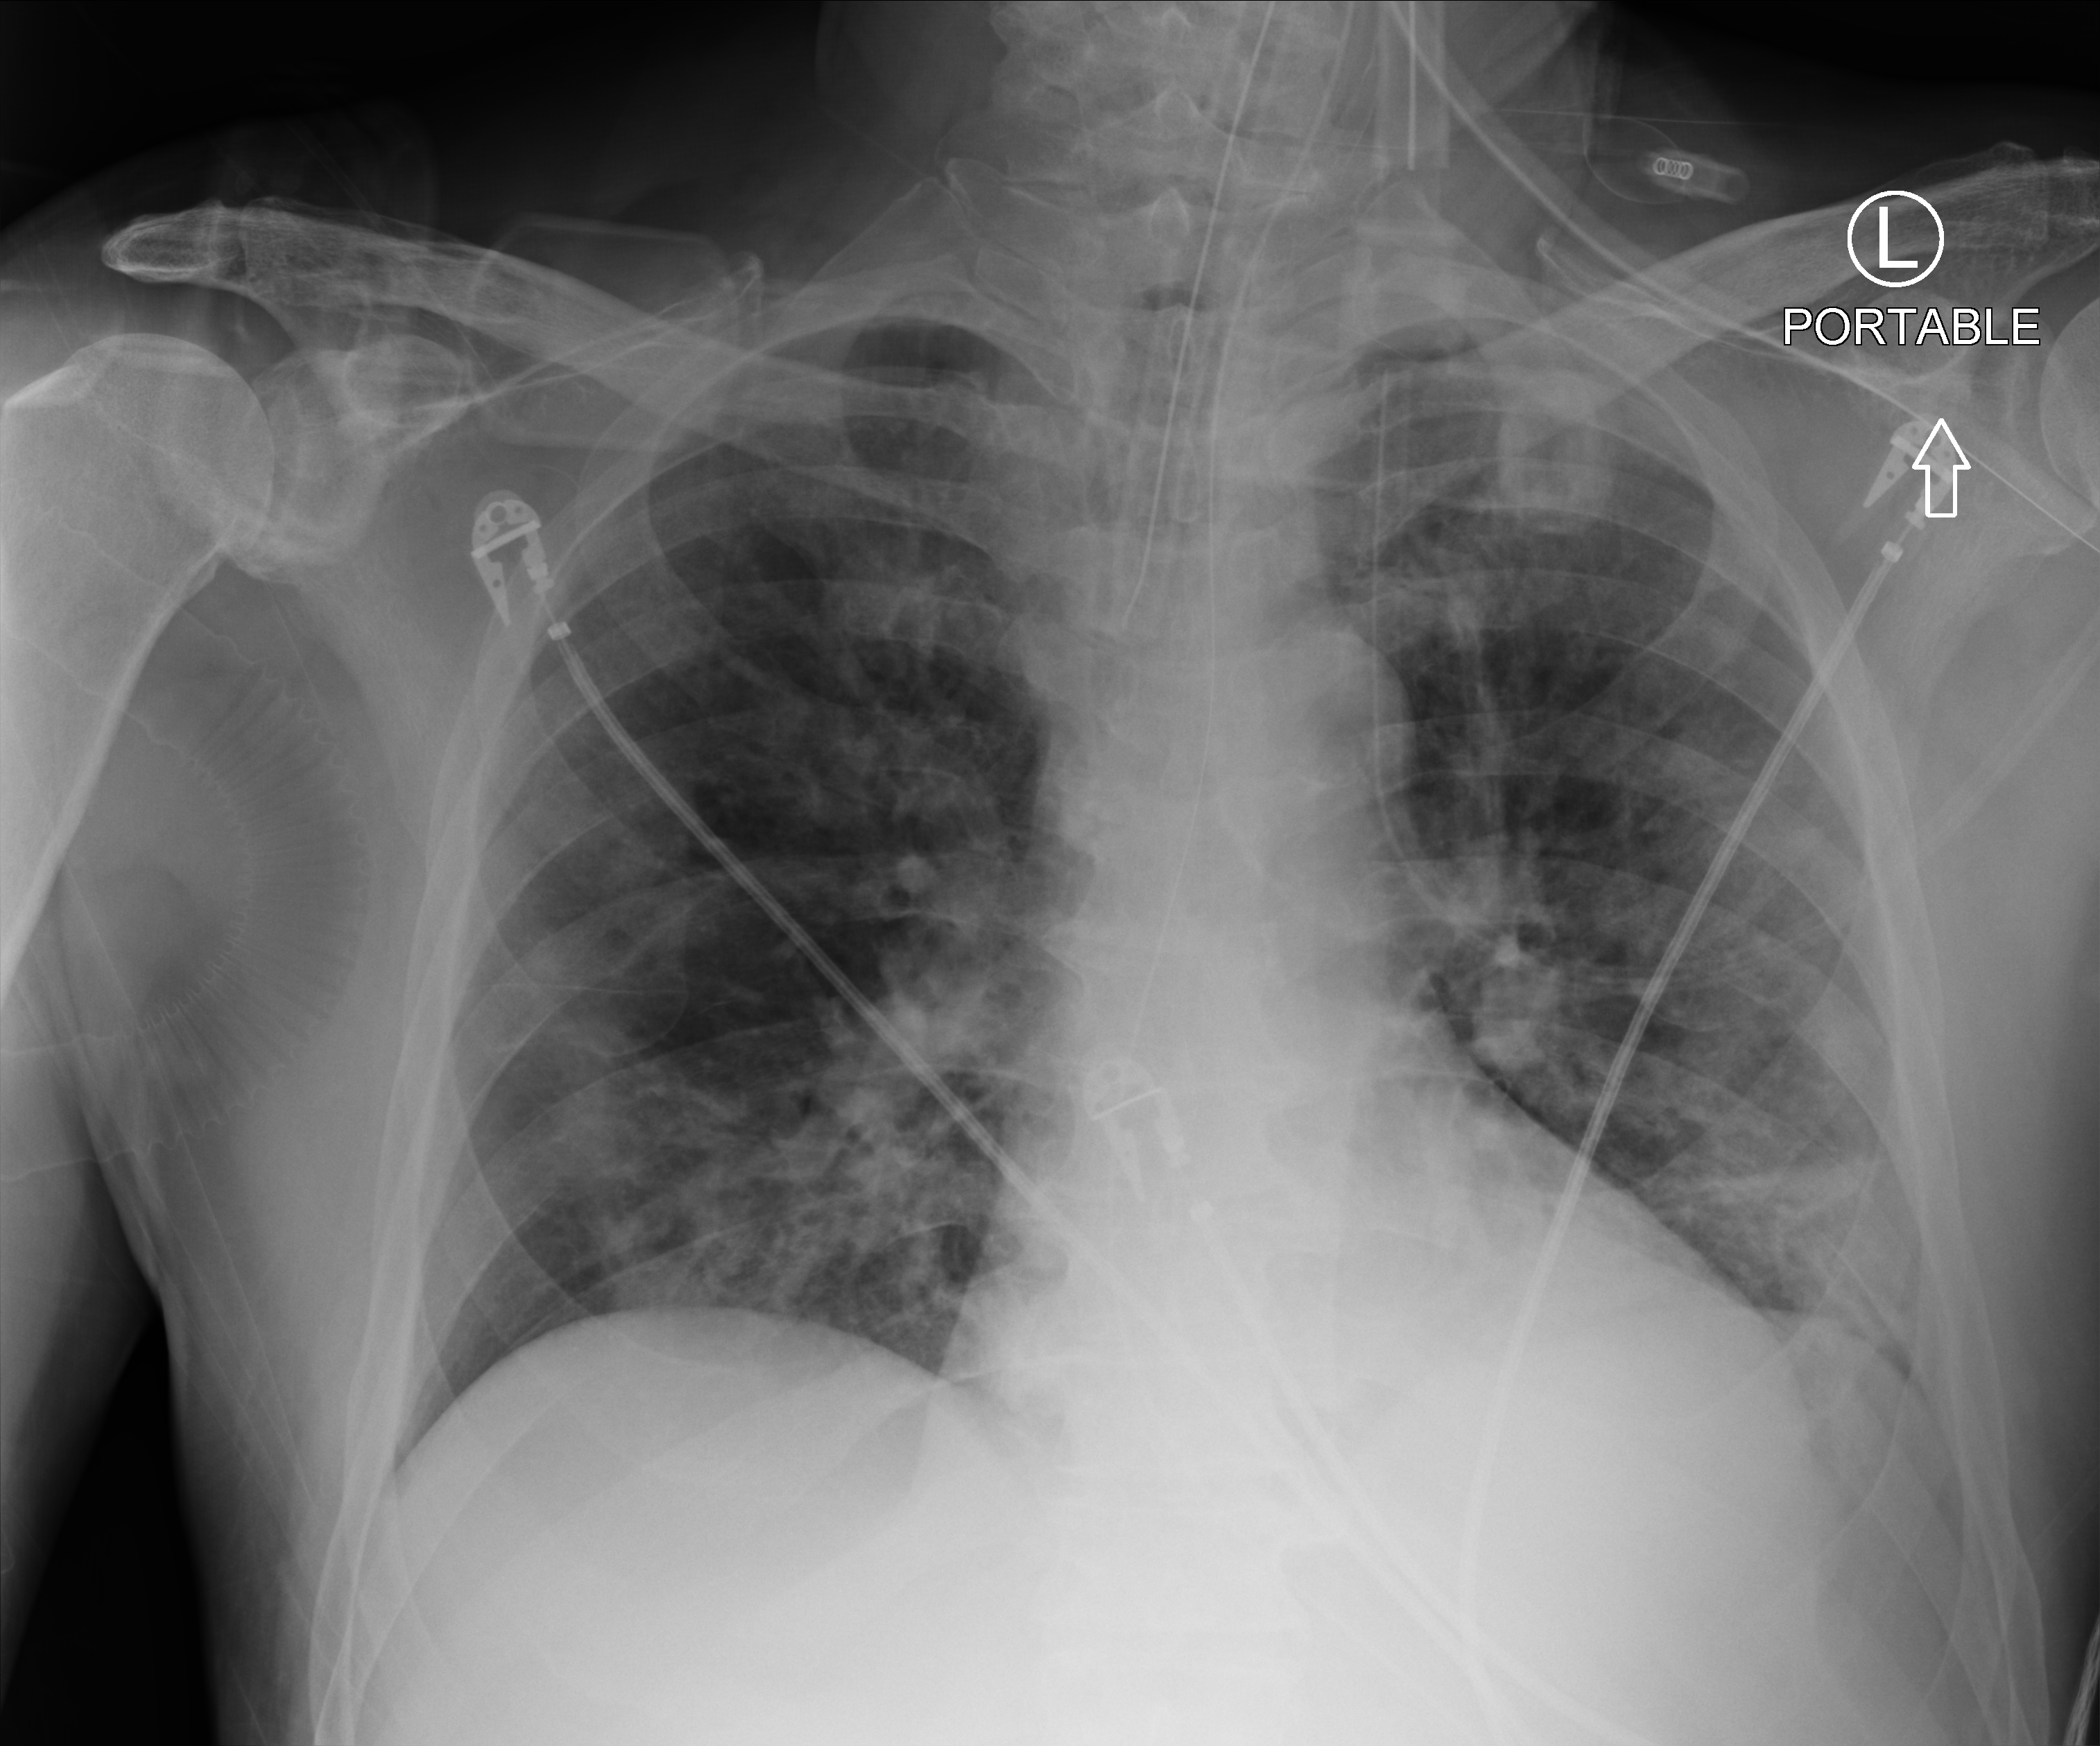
Frontal chest radiograph.
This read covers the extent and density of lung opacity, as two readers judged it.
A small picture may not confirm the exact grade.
Right lung: mixed opacity, mostly ground-glass, involving 51–75%. Left lung: mixed opacity, mostly ground-glass, involving 51–100% (readers differ).